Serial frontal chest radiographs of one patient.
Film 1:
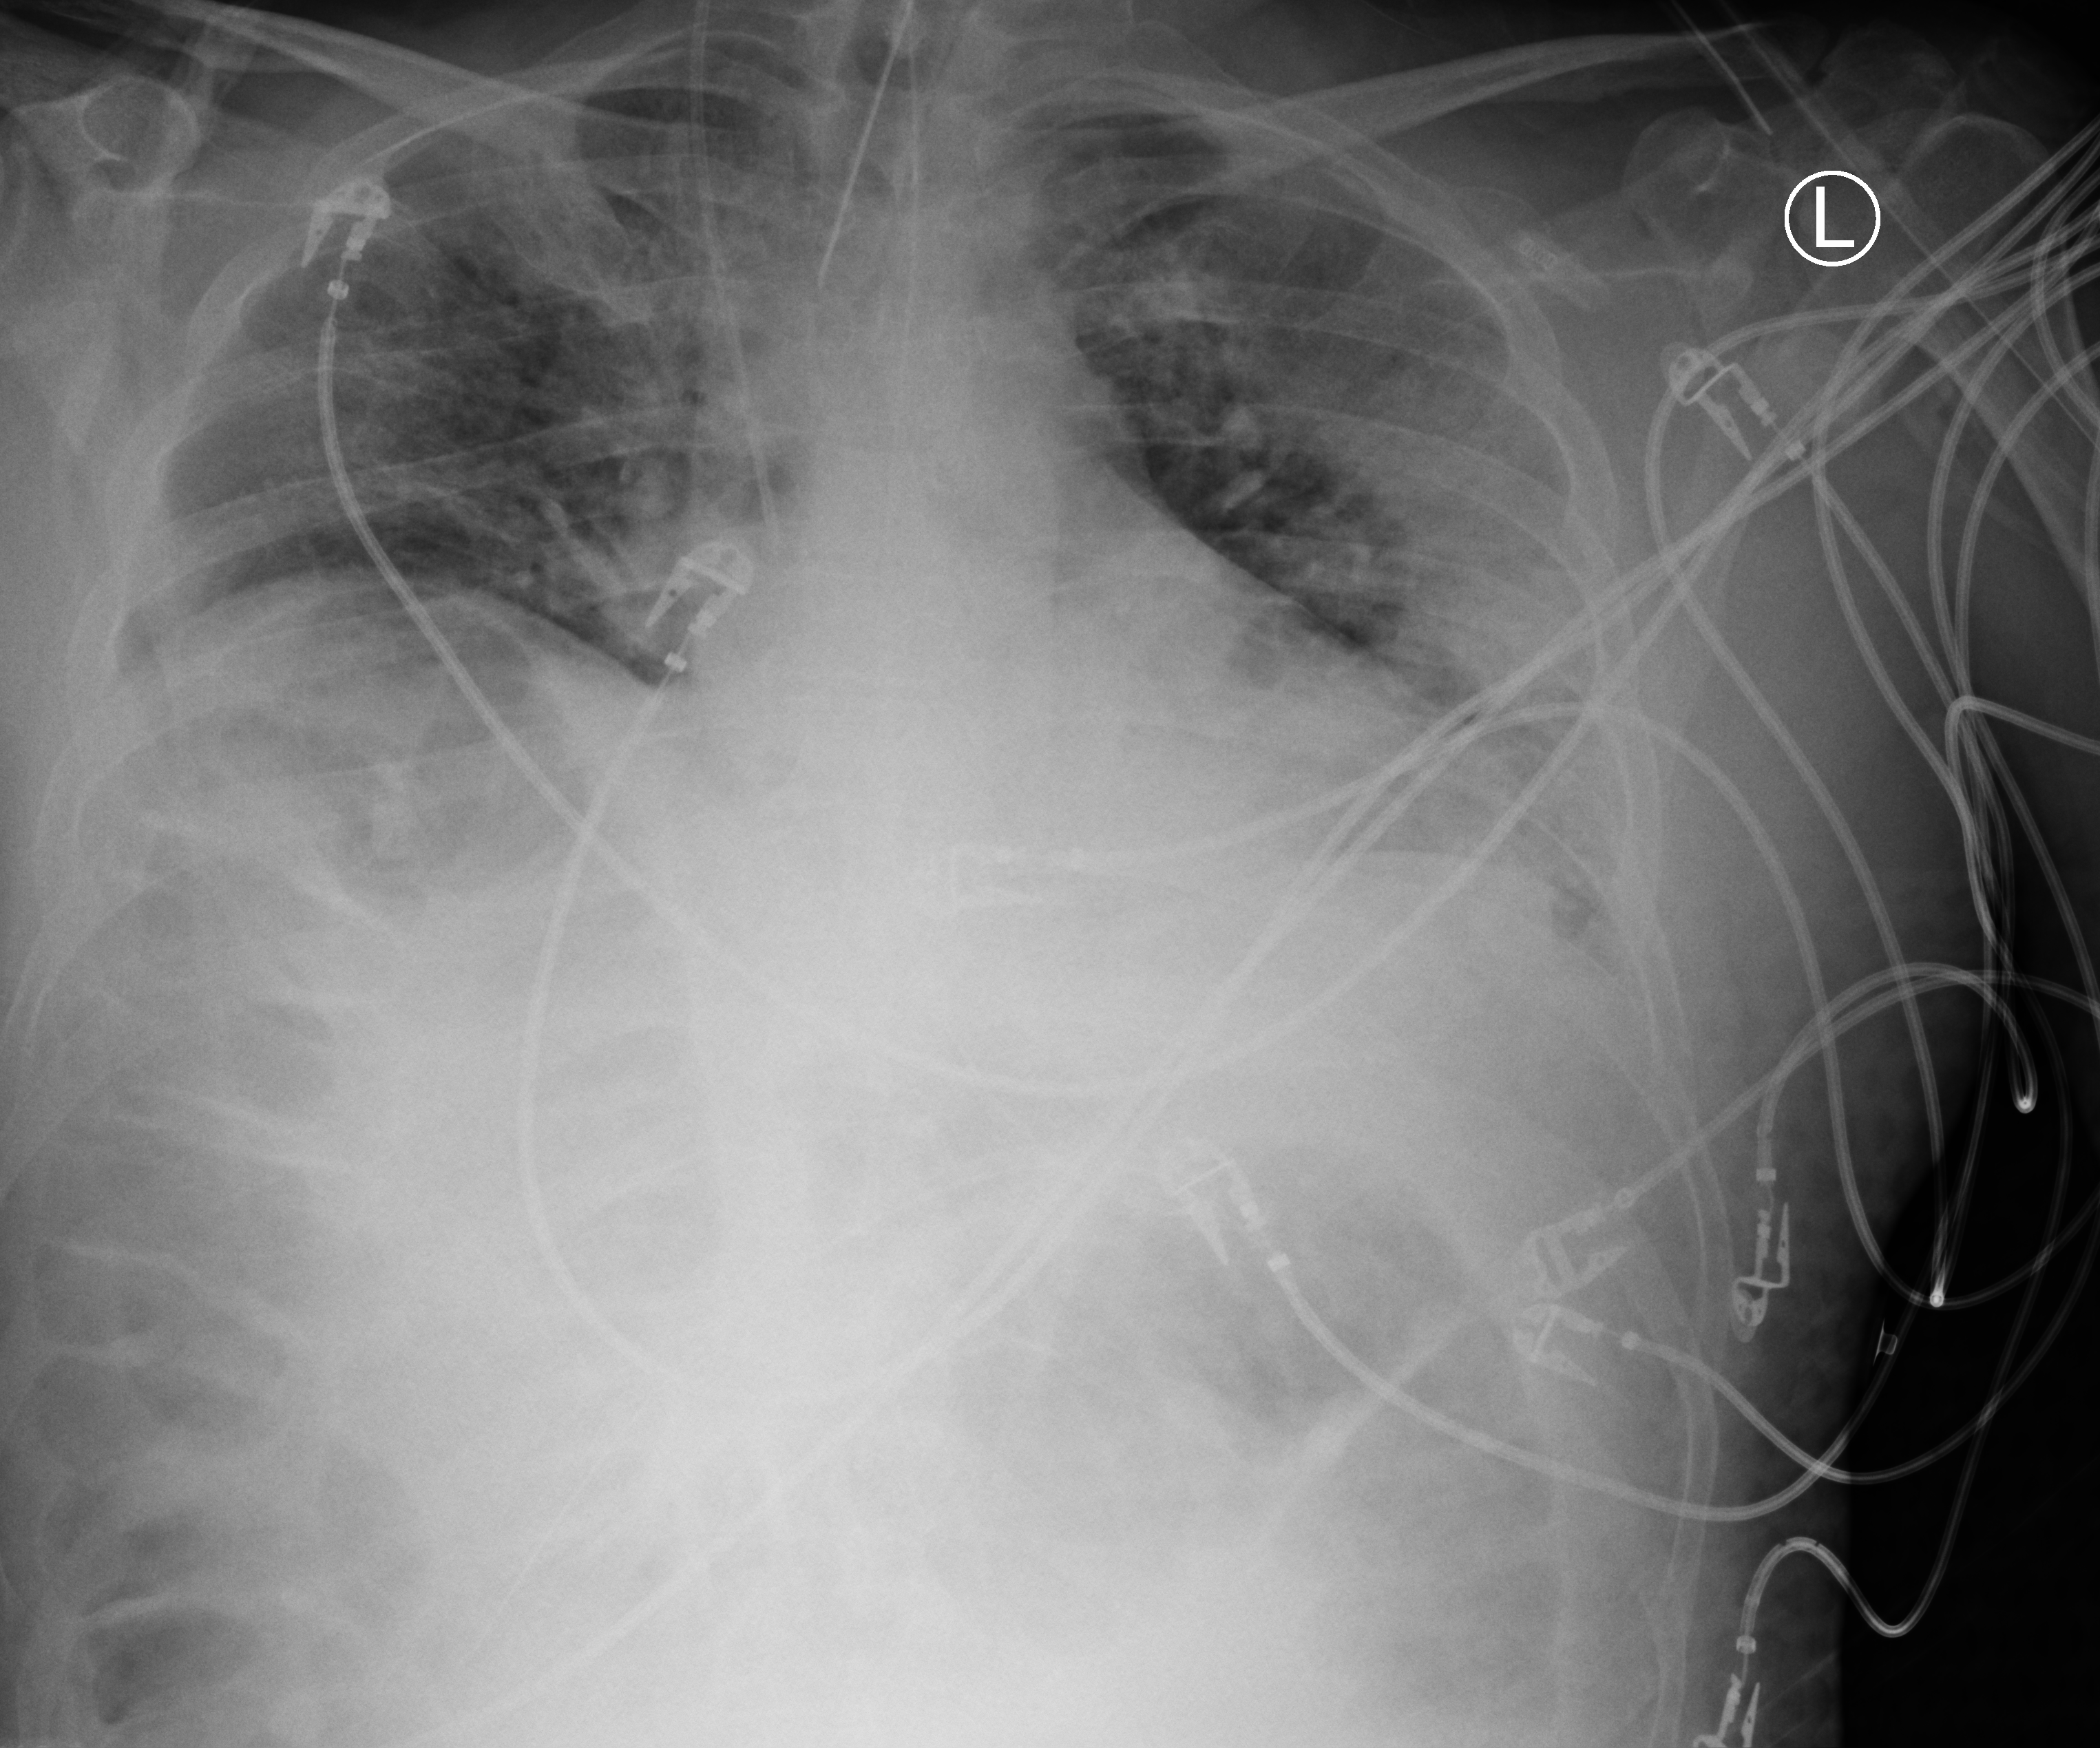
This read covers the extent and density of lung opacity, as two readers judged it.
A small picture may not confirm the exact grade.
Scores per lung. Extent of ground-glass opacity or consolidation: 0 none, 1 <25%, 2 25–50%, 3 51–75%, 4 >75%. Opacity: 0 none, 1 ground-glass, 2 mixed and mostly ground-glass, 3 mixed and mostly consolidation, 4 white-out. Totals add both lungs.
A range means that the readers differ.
Right lung extent 4, opacity 2; left lung extent 4, opacity 2. Mean totals: extent 8 of 8, opacity 4 of 8.
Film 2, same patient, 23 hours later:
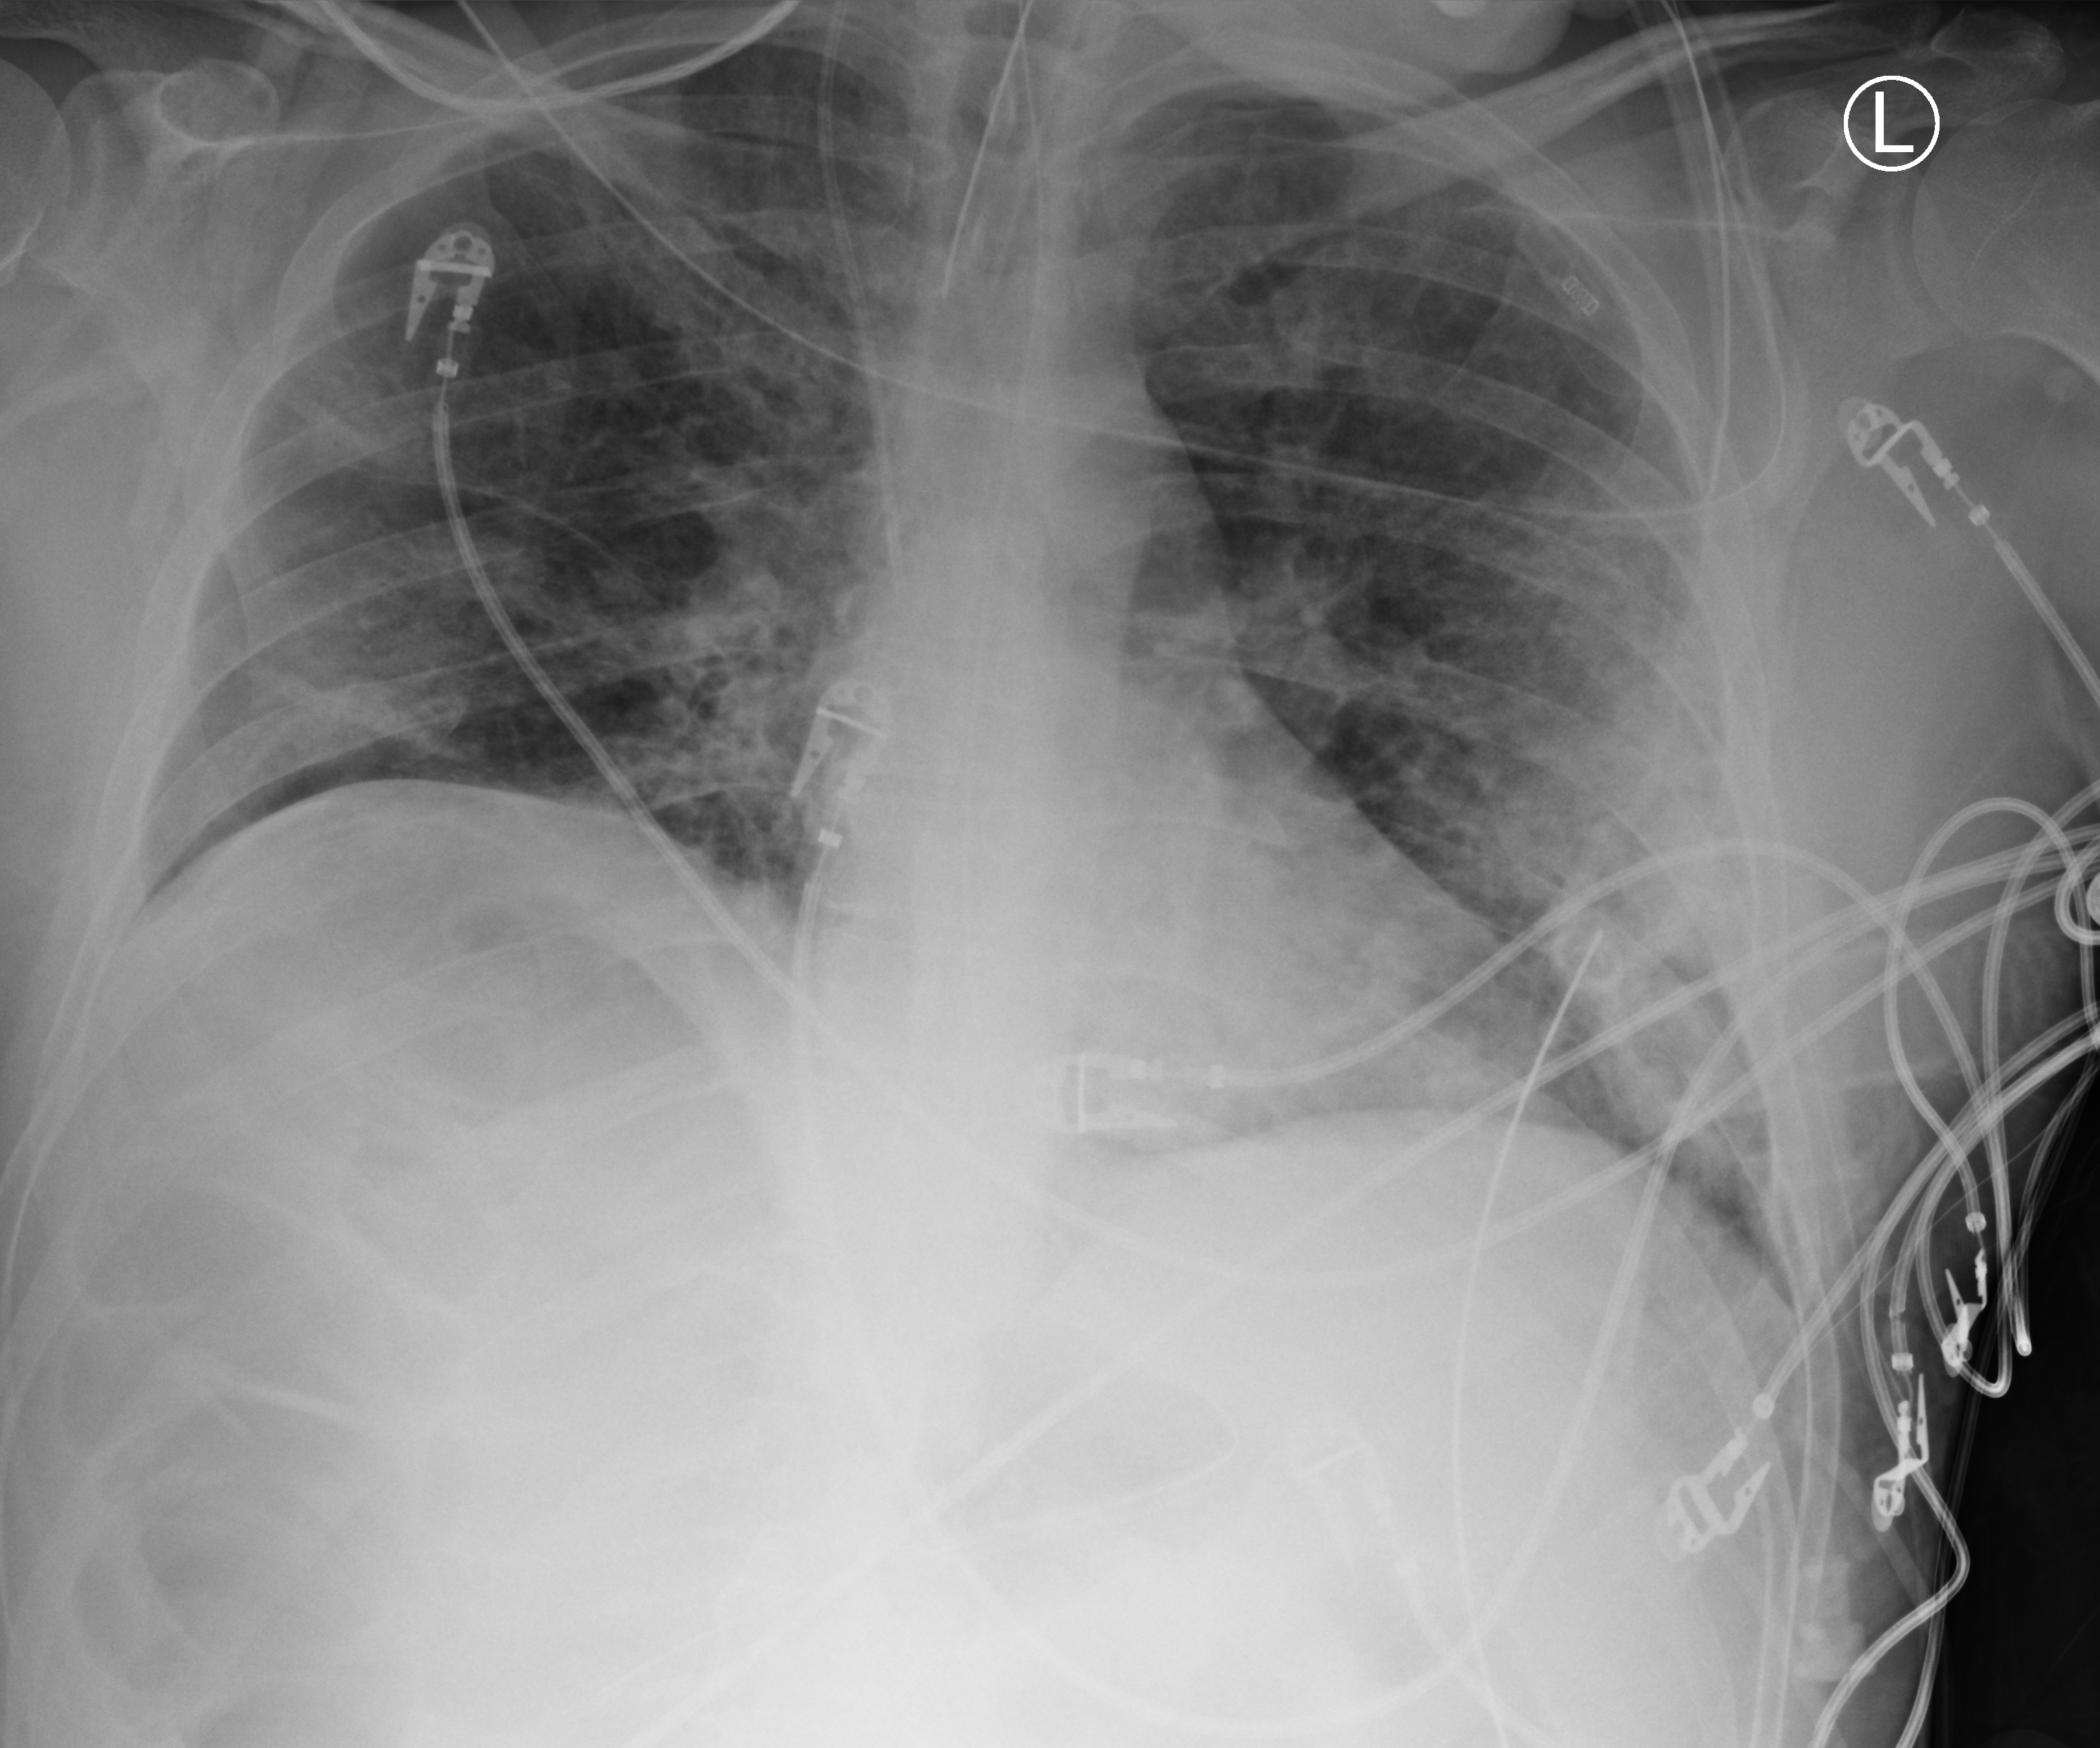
Right lung extent 4, opacity 2; left lung extent 4, opacity 2. Mean totals: extent 8 of 8, opacity 4 of 8.
Mean total extent is 8 of 8 on both the first and the last film.